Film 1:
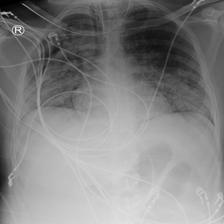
Frontal chest film.
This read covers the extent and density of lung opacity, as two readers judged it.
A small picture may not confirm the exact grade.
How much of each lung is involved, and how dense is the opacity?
Right lung: mixed opacity, mostly ground-glass, involving over 75%. Left lung: mixed opacity, mostly ground-glass, involving 25–75% (readers differ).
Note: right lung not entirely included.
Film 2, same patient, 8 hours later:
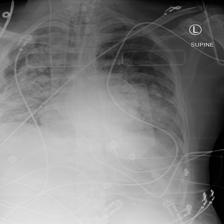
Right lung: mixed opacity, mostly ground-glass, involving 51–100% (readers differ). Left lung: mixed opacity, mostly ground-glass, involving 25–50%.
Mean total extent fell from 6.5 of 8 on the first film to 5.5 on the last.